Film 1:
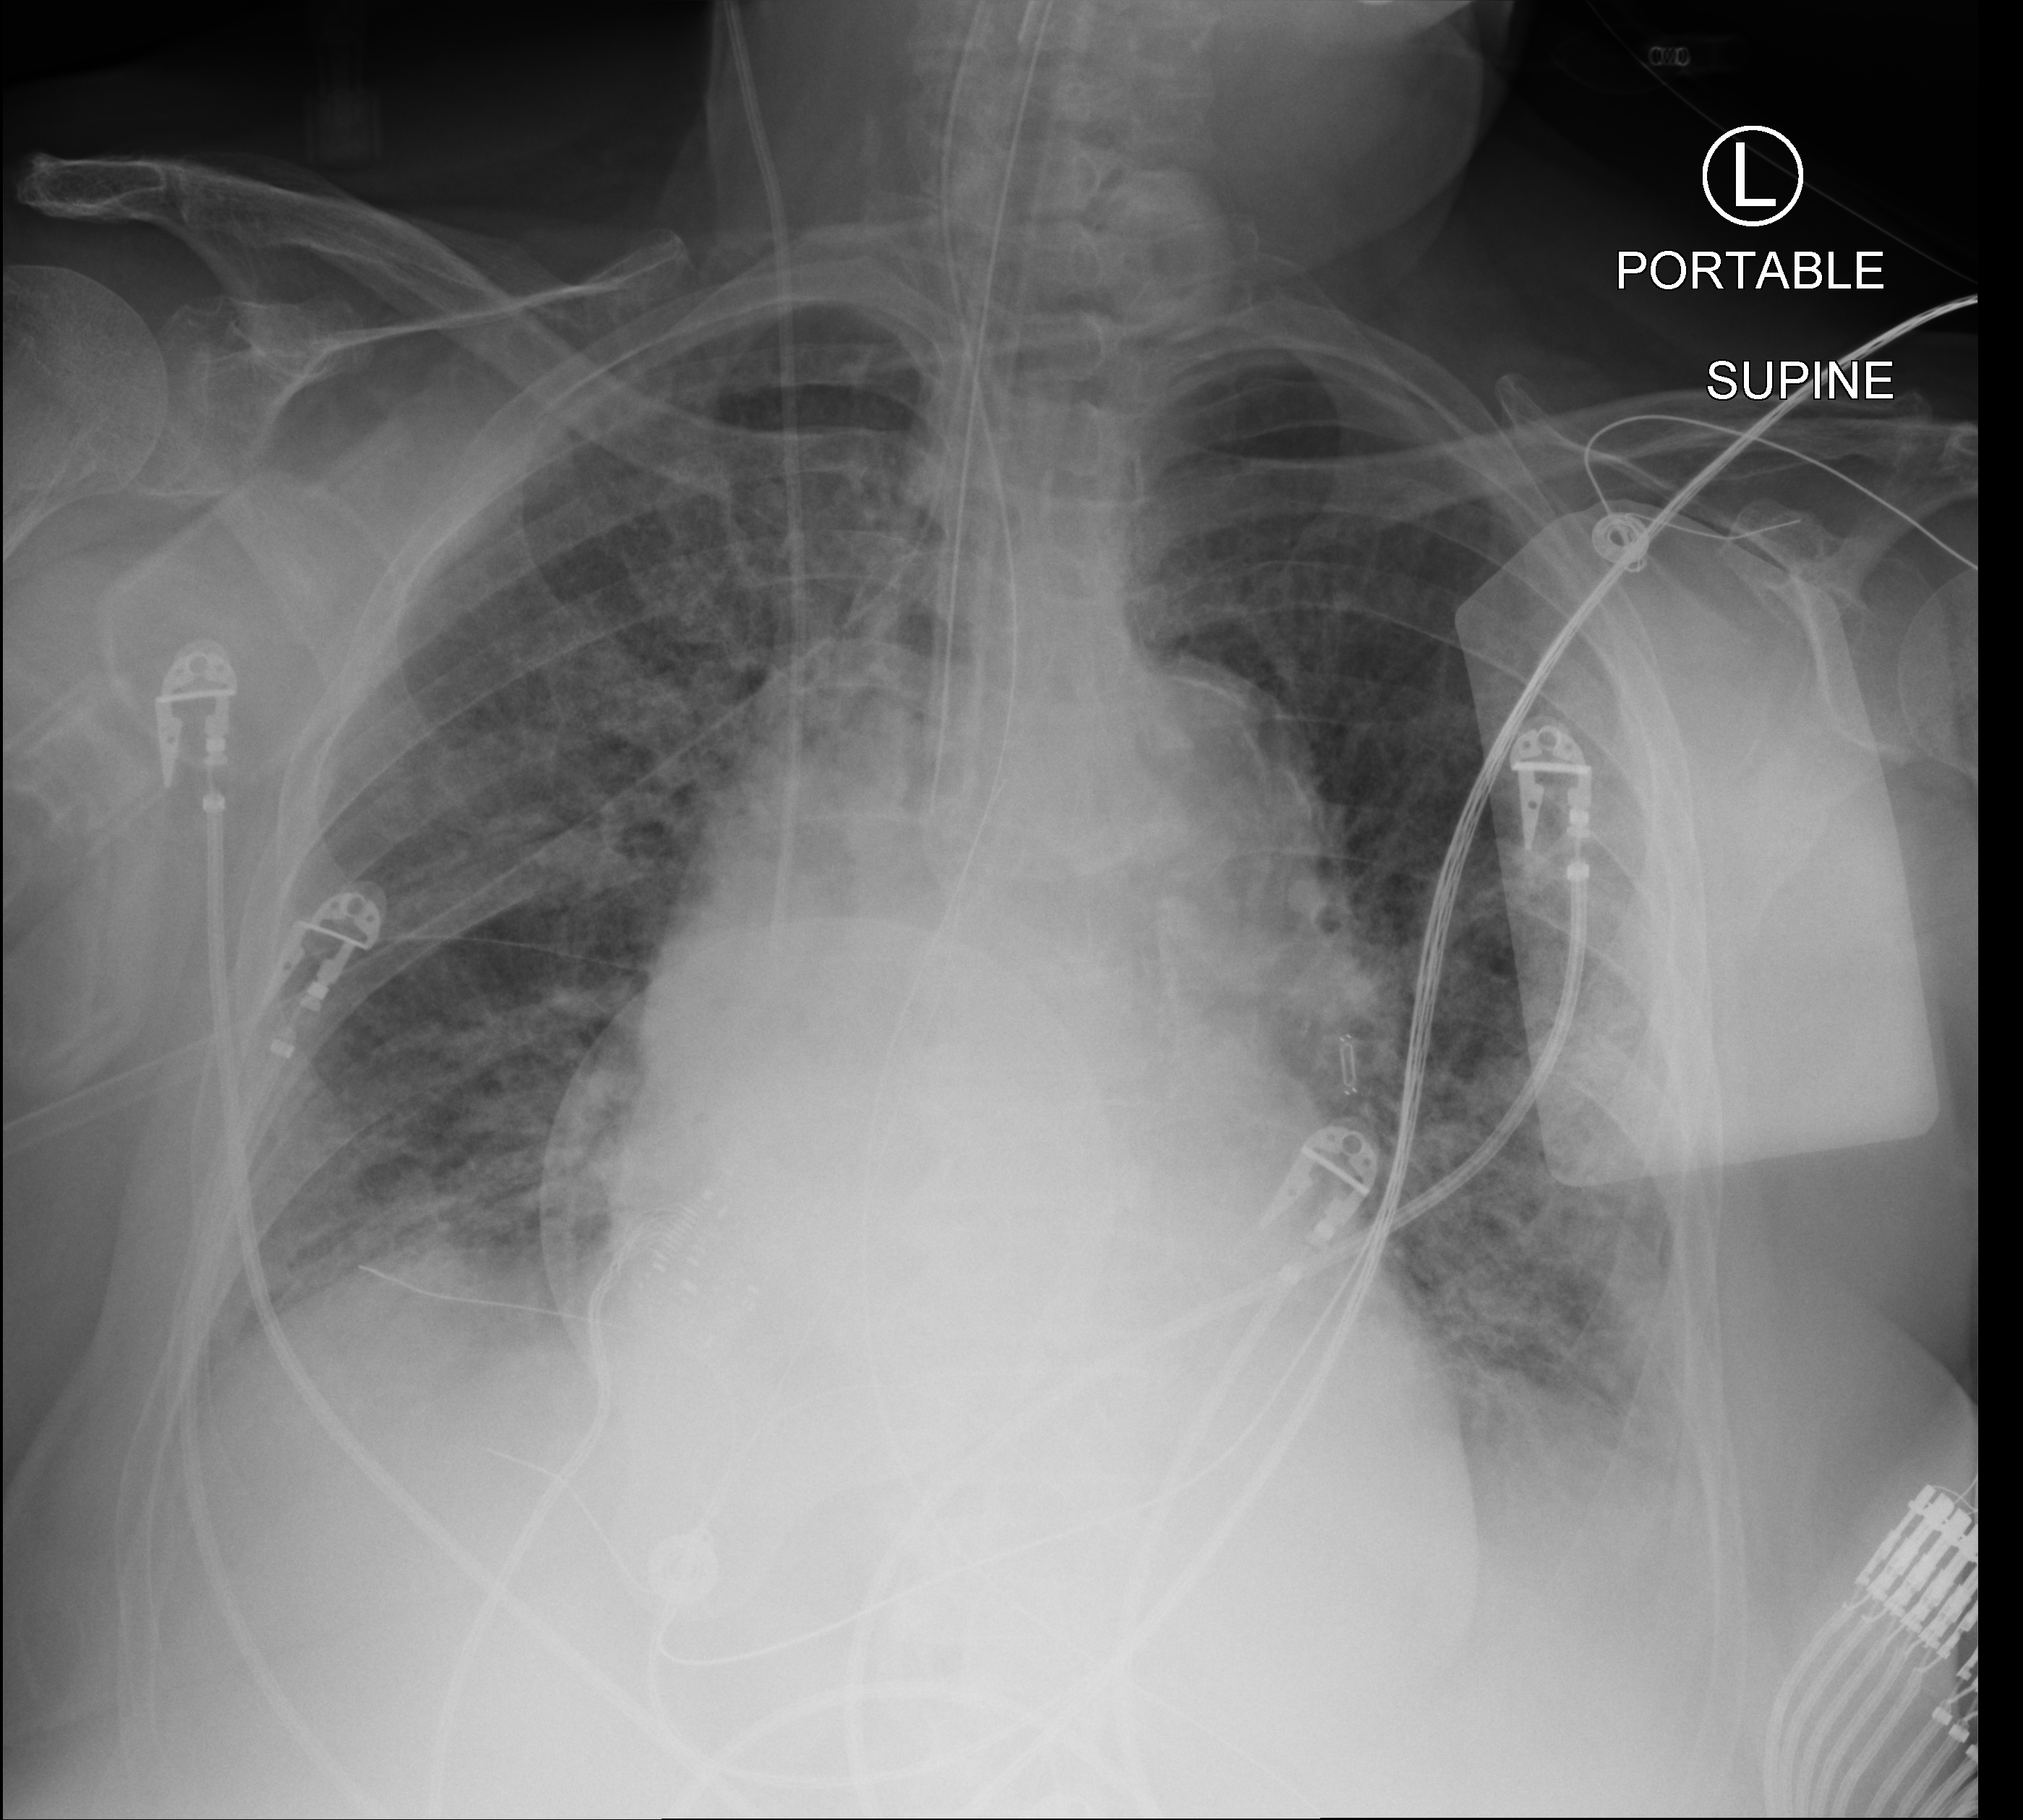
Chest X-ray, frontal view.
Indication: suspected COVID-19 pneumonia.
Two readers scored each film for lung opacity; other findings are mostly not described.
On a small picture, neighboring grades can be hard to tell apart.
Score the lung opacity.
Right lung: one reader saw ground-glass opacity, involving 51–75%; the other saw mixed opacity, mostly ground-glass, involving over 75%. Left lung: one reader saw ground-glass opacity, involving 25–50%; the other saw mixed opacity, mostly ground-glass, involving 51–75%.
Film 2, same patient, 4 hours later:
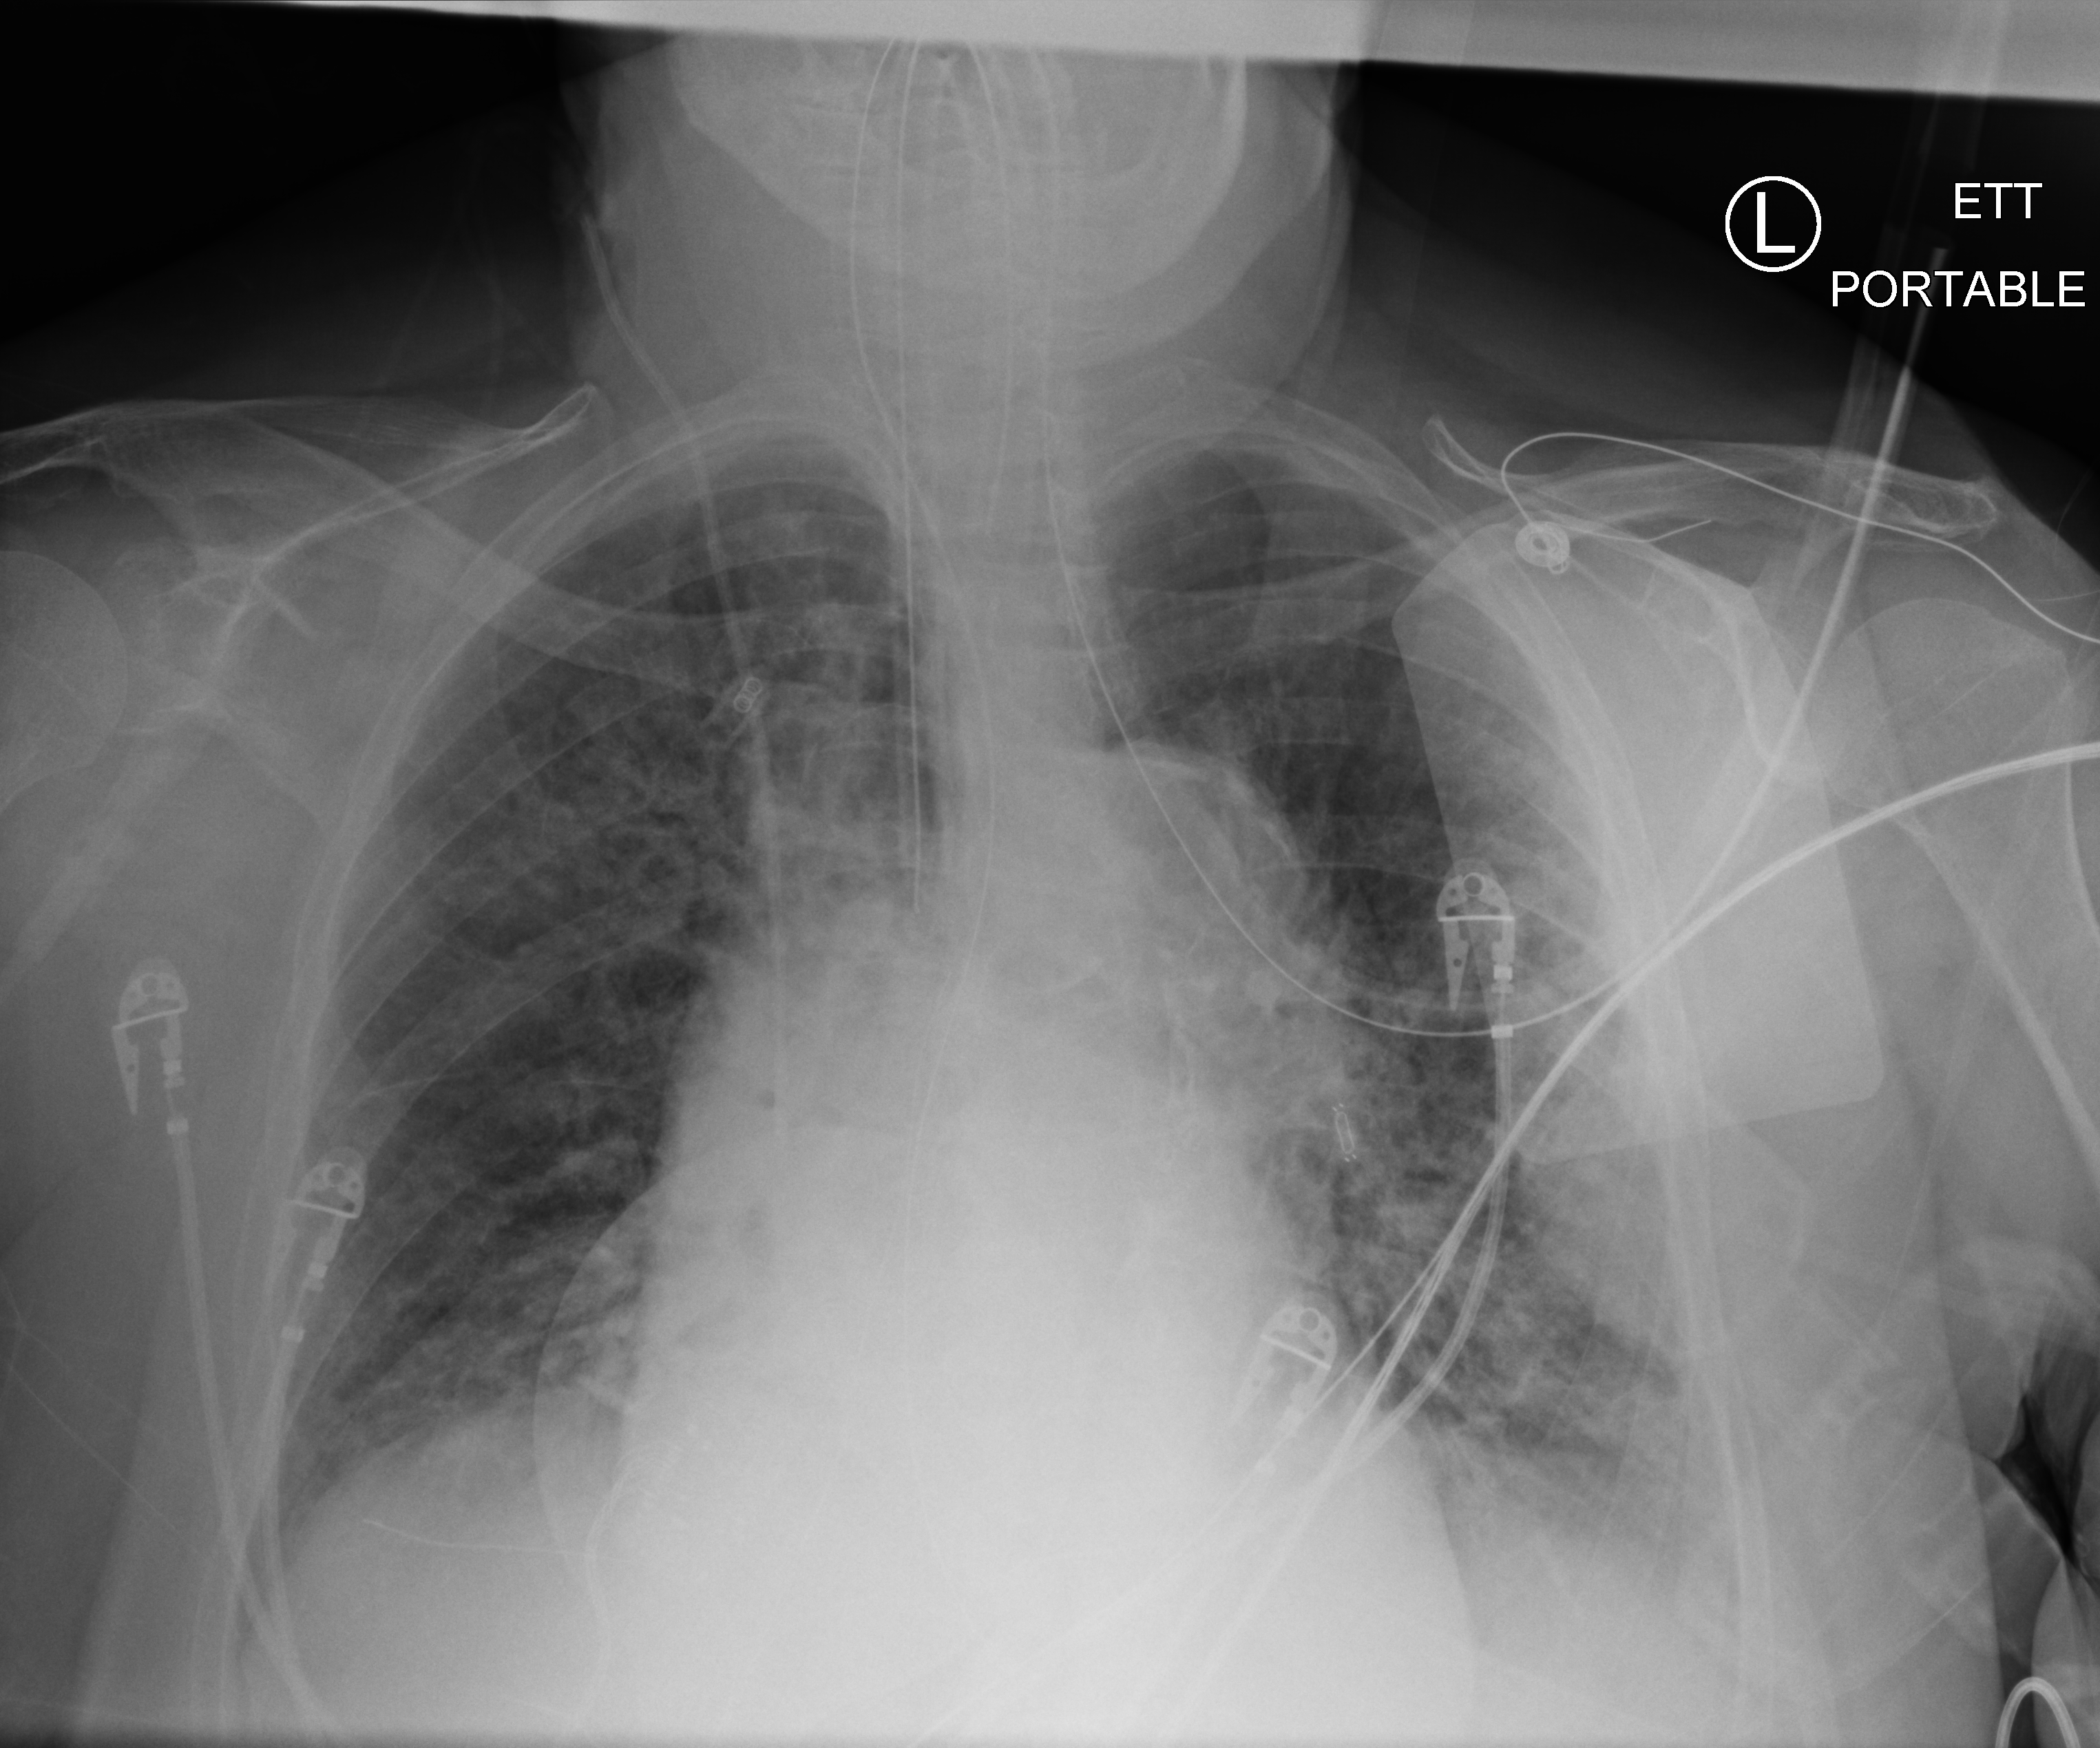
Right lung: one reader saw ground-glass opacity, involving 51–75%; the other saw mixed opacity, mostly ground-glass, involving over 75%. Left lung: one reader saw ground-glass opacity, involving 25–50%; the other saw mixed opacity, mostly ground-glass, involving 51–75%.
Note: pacer pads limit evaluation of the left lung.
The first and last films have the same mean total extent, 6 of 8.